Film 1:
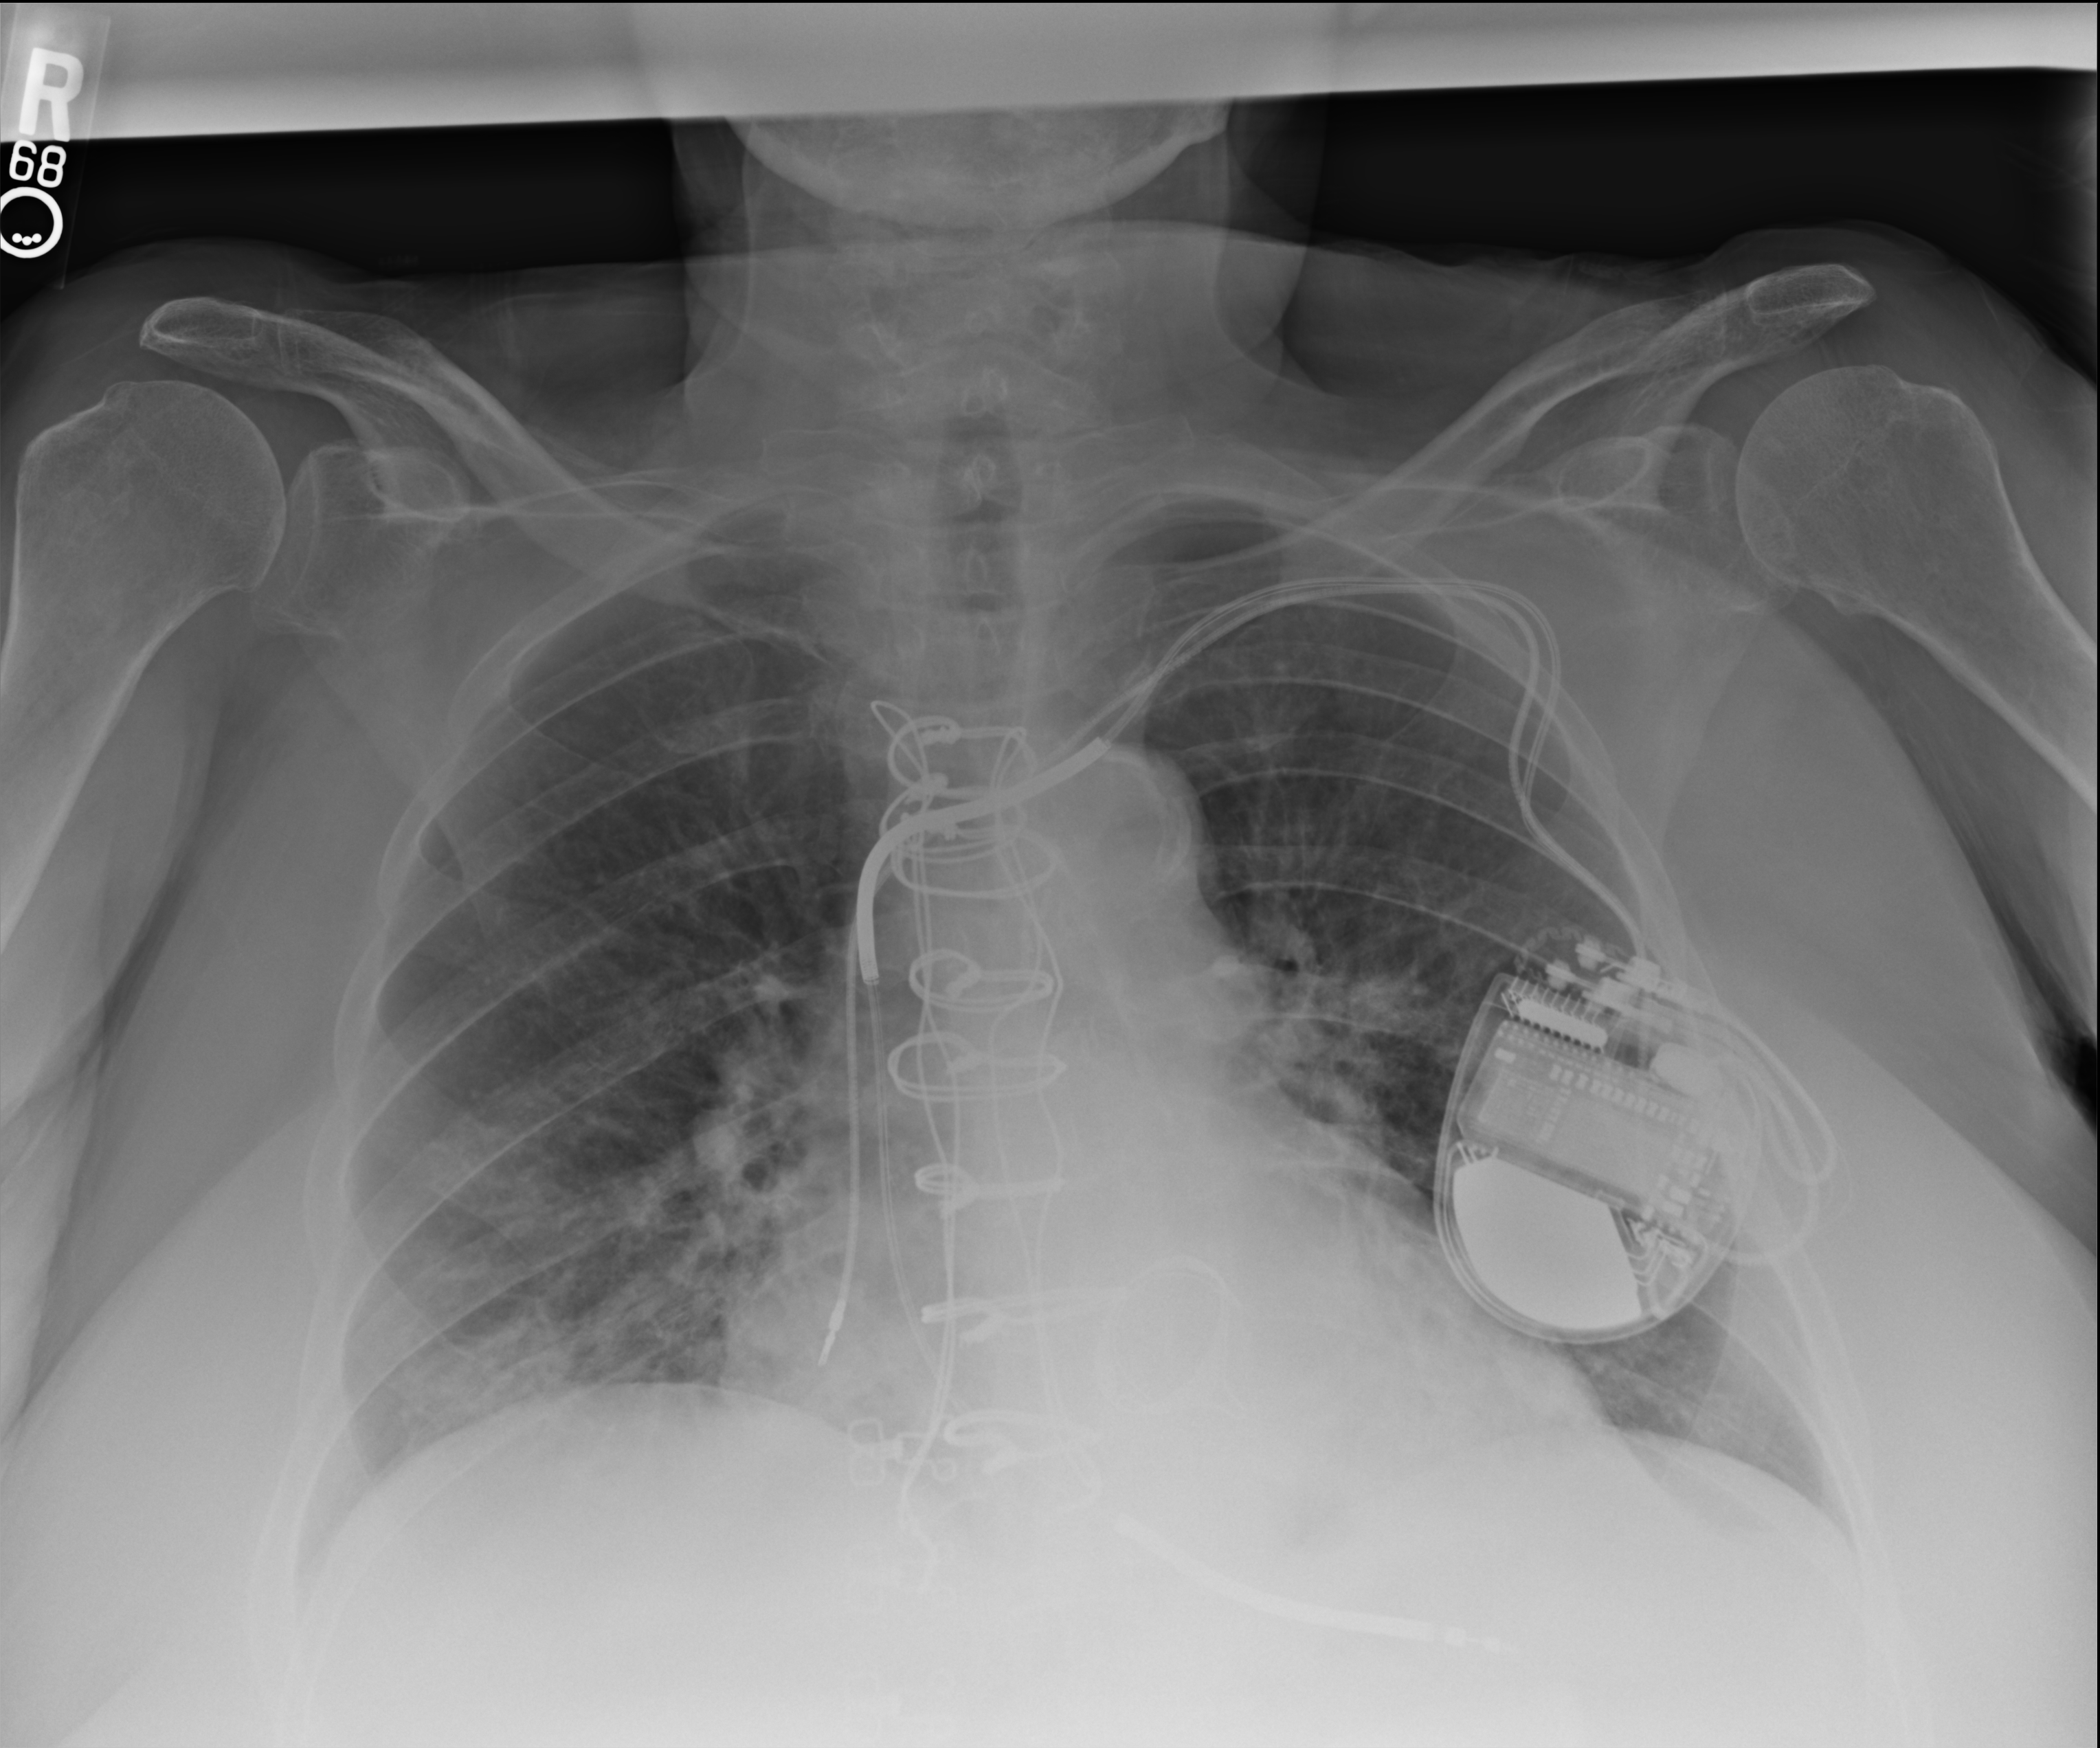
Chest X-ray, frontal view.
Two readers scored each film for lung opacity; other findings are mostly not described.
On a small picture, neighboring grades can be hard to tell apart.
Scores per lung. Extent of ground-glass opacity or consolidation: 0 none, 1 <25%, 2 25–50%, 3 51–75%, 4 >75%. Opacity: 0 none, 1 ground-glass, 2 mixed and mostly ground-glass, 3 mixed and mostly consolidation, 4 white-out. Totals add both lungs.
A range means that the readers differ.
Right lung extent 2, opacity 1–2; left lung extent 1–2, opacity 2. Mean totals: extent 3.5 of 8, opacity 3.5 of 8.
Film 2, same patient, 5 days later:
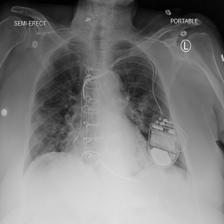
Right lung extent 2, opacity 1–2; left lung extent 2, opacity 2. Mean totals: extent 4 of 8, opacity 3.5 of 8.
From the first film to the last, mean total extent rose from 3.5 to 4 of 8.